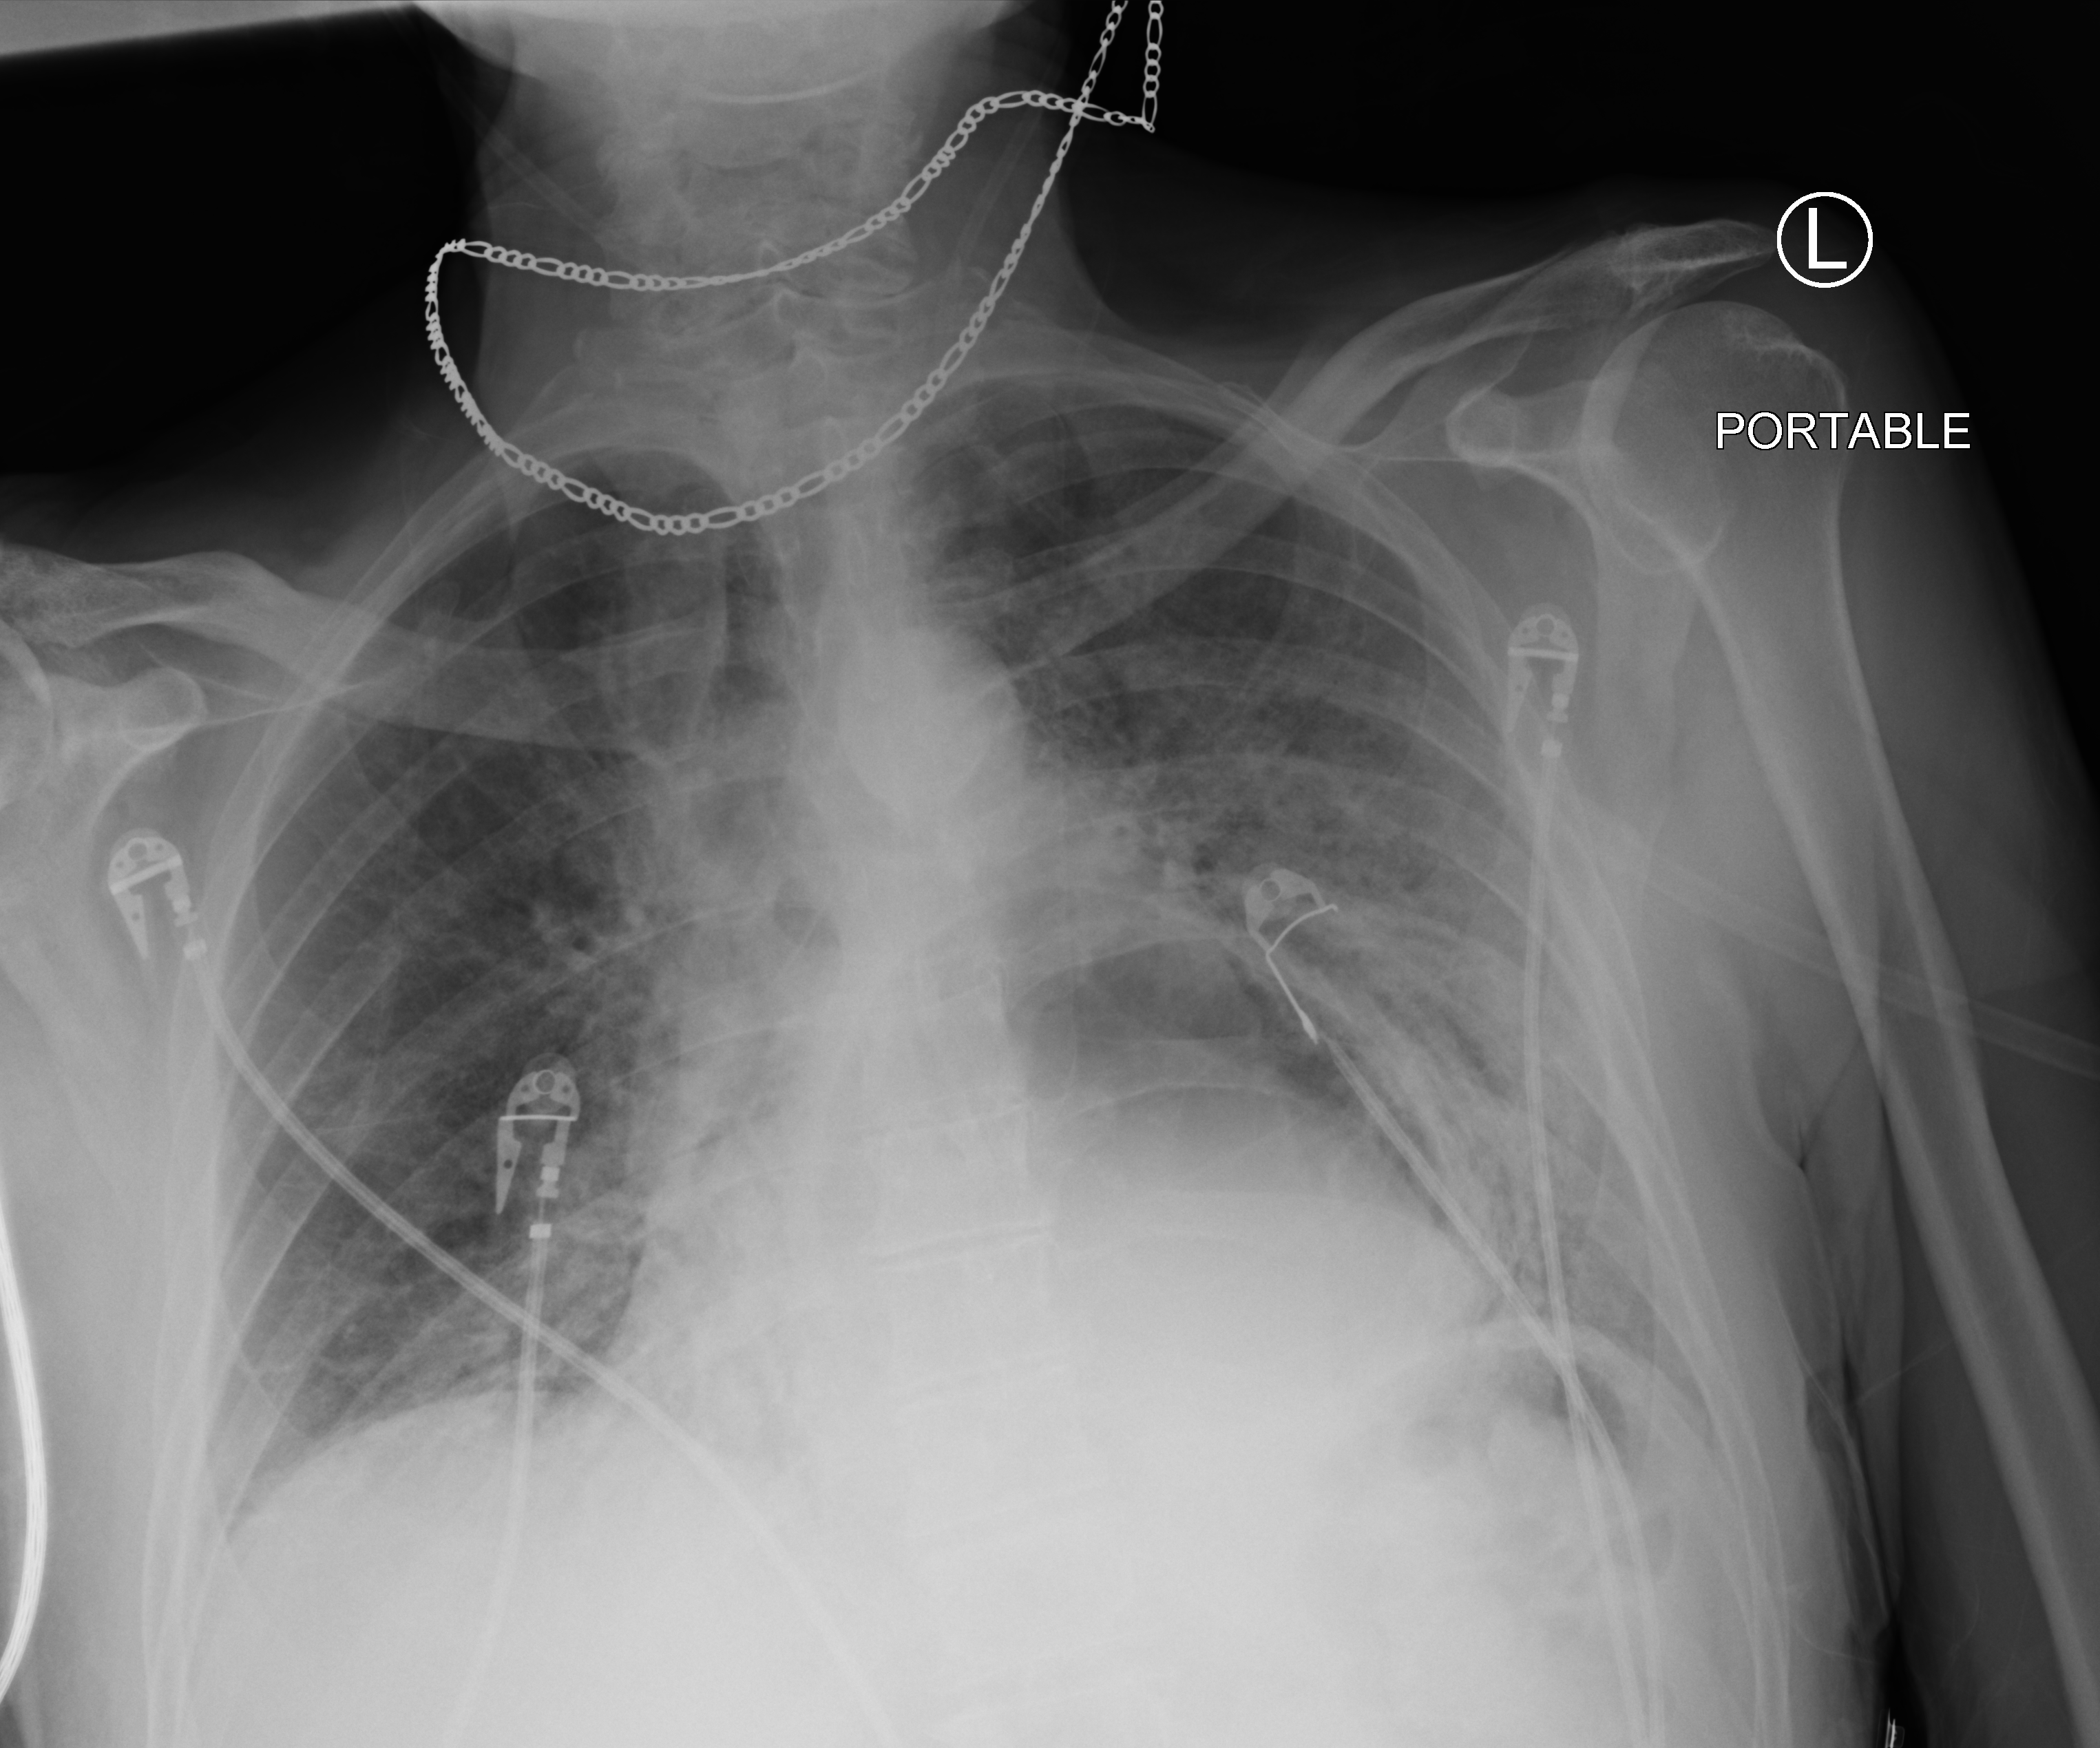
Frontal chest radiograph.
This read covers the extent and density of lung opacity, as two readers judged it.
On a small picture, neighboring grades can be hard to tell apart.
Right lung: one reader saw mixed opacity, mostly ground-glass, involving under 25%; the other saw ground-glass opacity, involving under 25%. Left lung: mixed opacity, mostly consolidation, involving 51–75%.